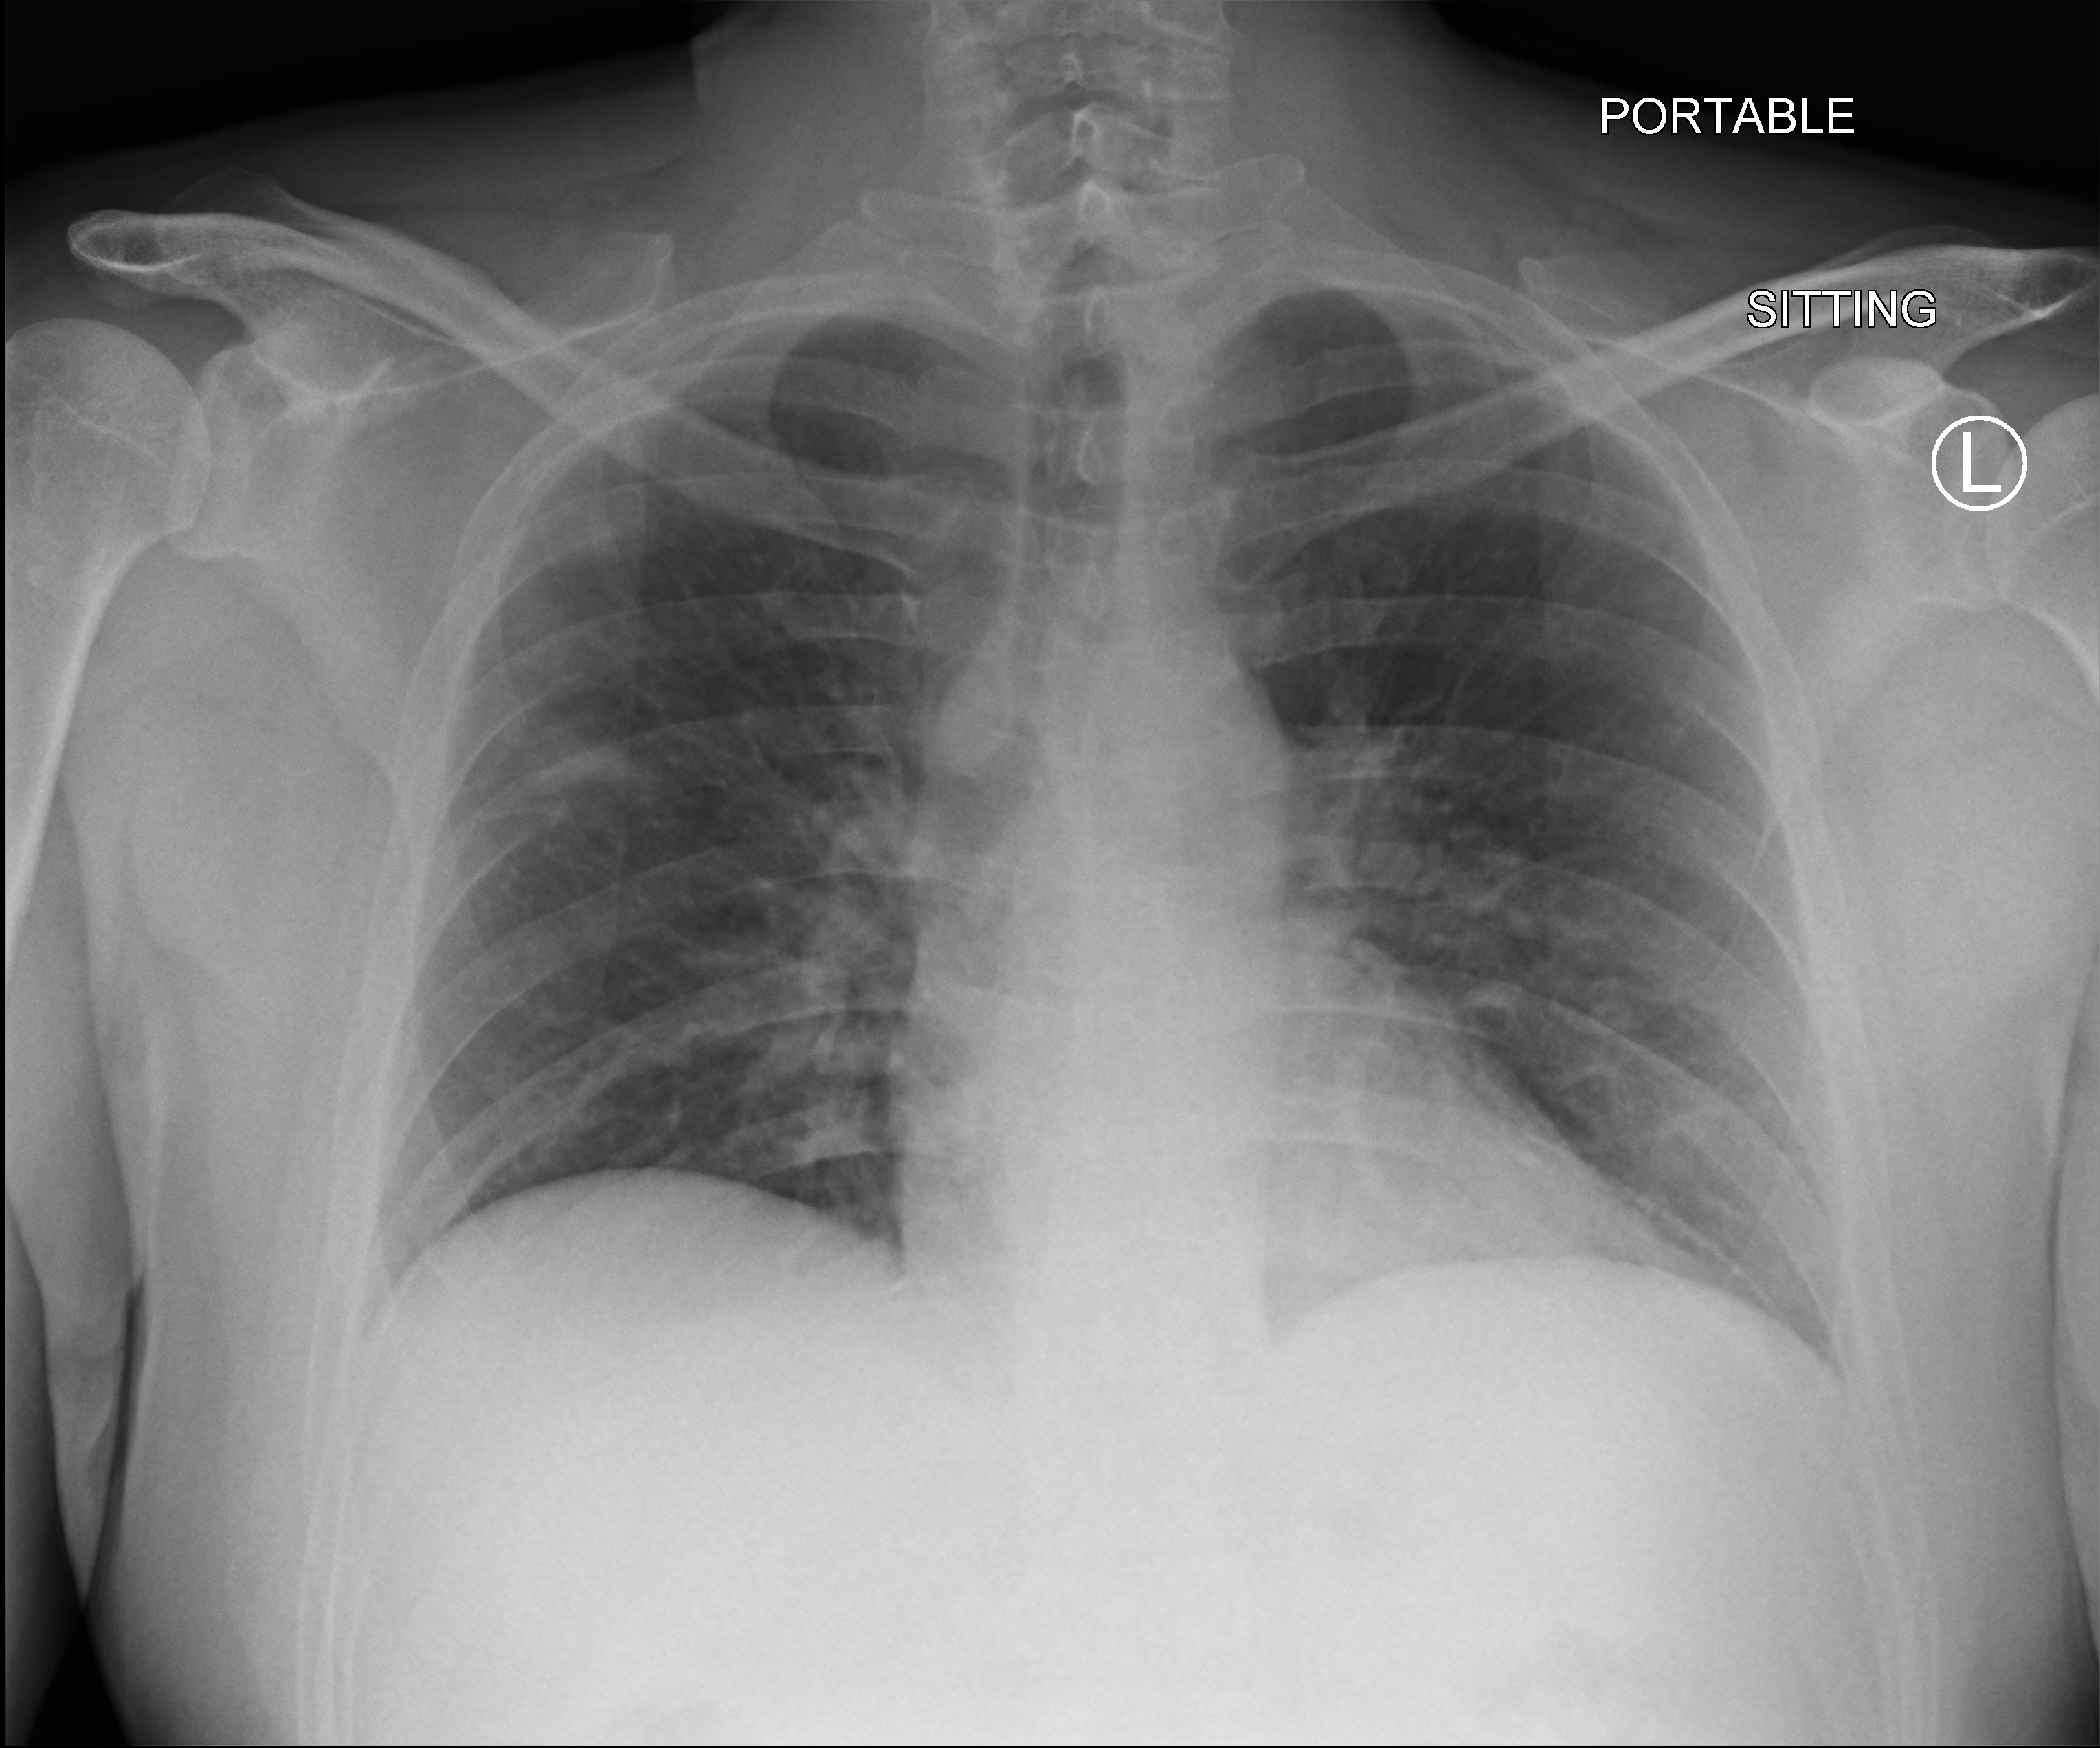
Frontal chest radiograph.
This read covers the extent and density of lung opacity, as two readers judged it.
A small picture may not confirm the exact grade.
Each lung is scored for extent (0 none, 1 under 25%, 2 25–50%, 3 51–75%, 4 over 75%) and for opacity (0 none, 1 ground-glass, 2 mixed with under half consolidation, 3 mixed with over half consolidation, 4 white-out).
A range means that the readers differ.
Right lung extent 1–2, opacity 1; left lung extent 1–2, opacity 1. Mean totals: extent 3 of 8, opacity 2 of 8.